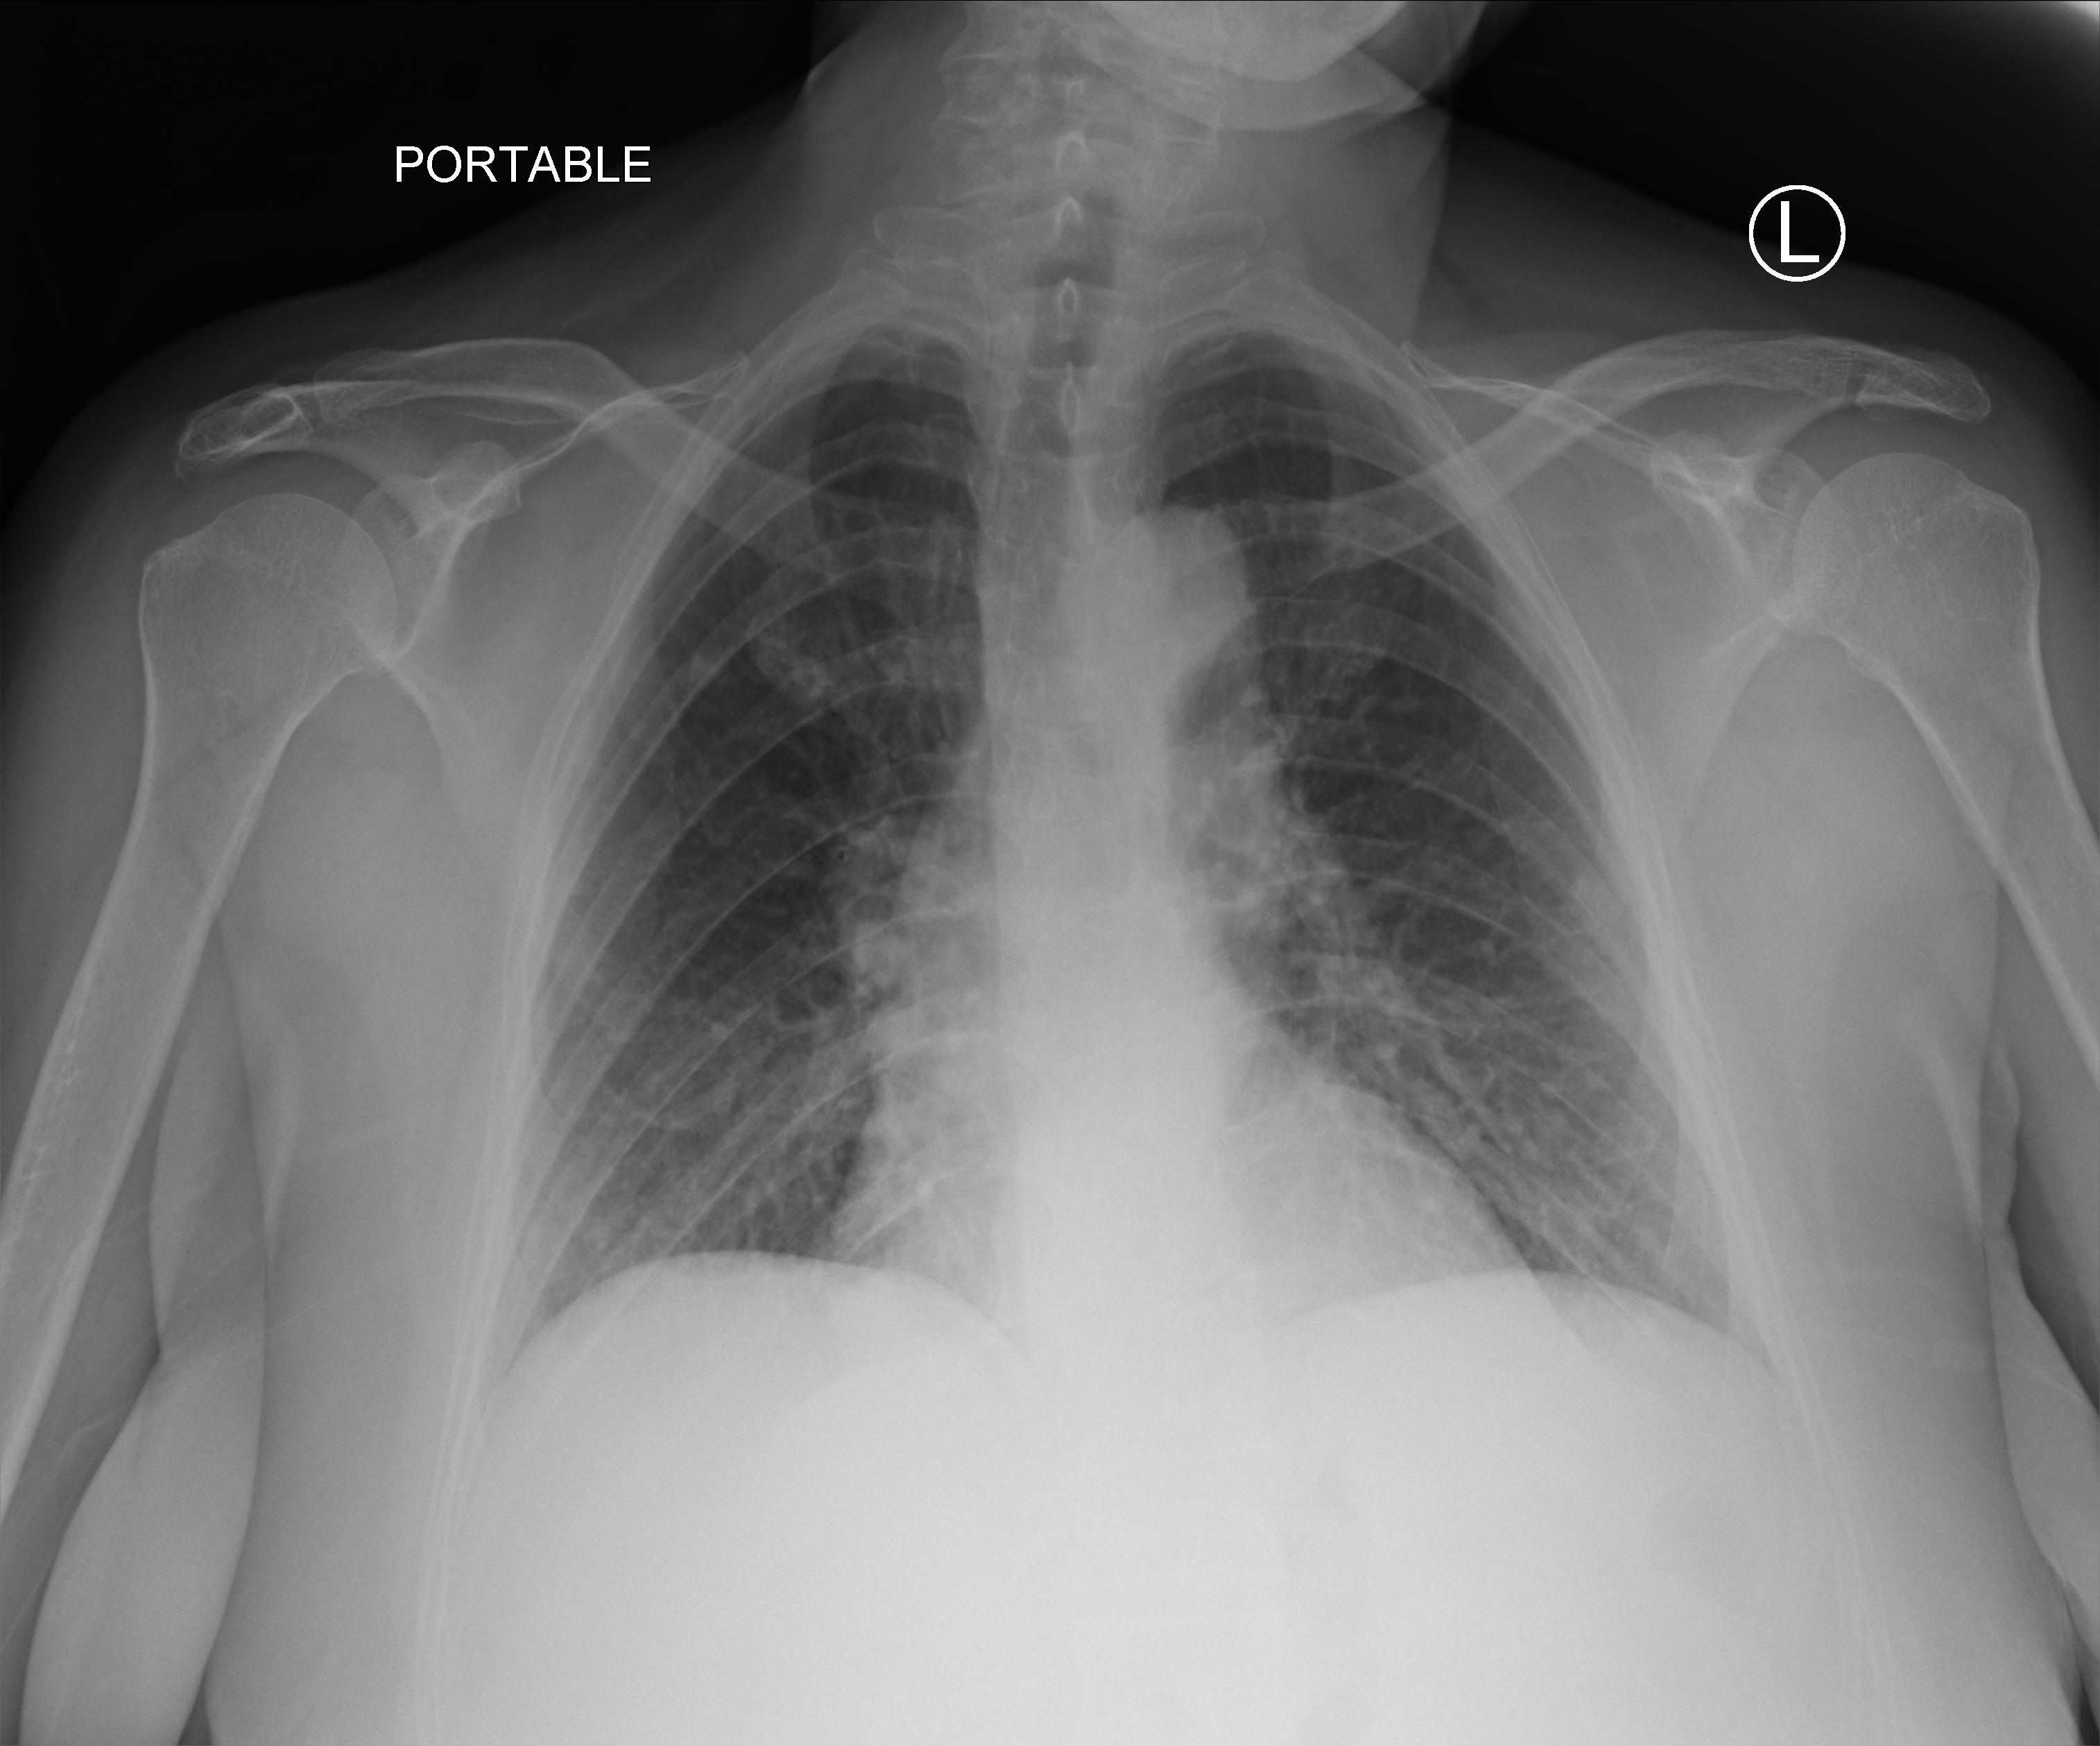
Frontal chest film.
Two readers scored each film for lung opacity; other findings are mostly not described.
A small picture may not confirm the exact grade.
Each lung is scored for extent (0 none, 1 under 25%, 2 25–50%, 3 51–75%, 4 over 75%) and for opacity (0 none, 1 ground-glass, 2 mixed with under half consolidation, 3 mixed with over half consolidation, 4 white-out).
Reader 1: extent right 1, left 1 (total 2); opacity right 1, left 1 (total 2).
Reader 2: extent right 1, left 1 (total 2); opacity right 1, left 1 (total 2).